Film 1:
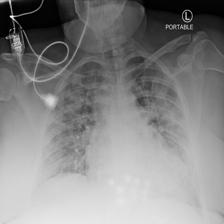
Chest X-ray, frontal view.
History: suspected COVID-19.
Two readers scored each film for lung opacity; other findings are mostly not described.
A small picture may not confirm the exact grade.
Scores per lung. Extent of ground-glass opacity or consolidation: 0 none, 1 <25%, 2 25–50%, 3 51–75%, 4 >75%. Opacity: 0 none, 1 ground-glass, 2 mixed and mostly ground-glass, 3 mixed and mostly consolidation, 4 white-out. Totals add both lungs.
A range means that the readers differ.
Right lung extent 4, opacity 3; left lung extent 4, opacity 3. Mean totals: extent 8 of 8, opacity 6 of 8.
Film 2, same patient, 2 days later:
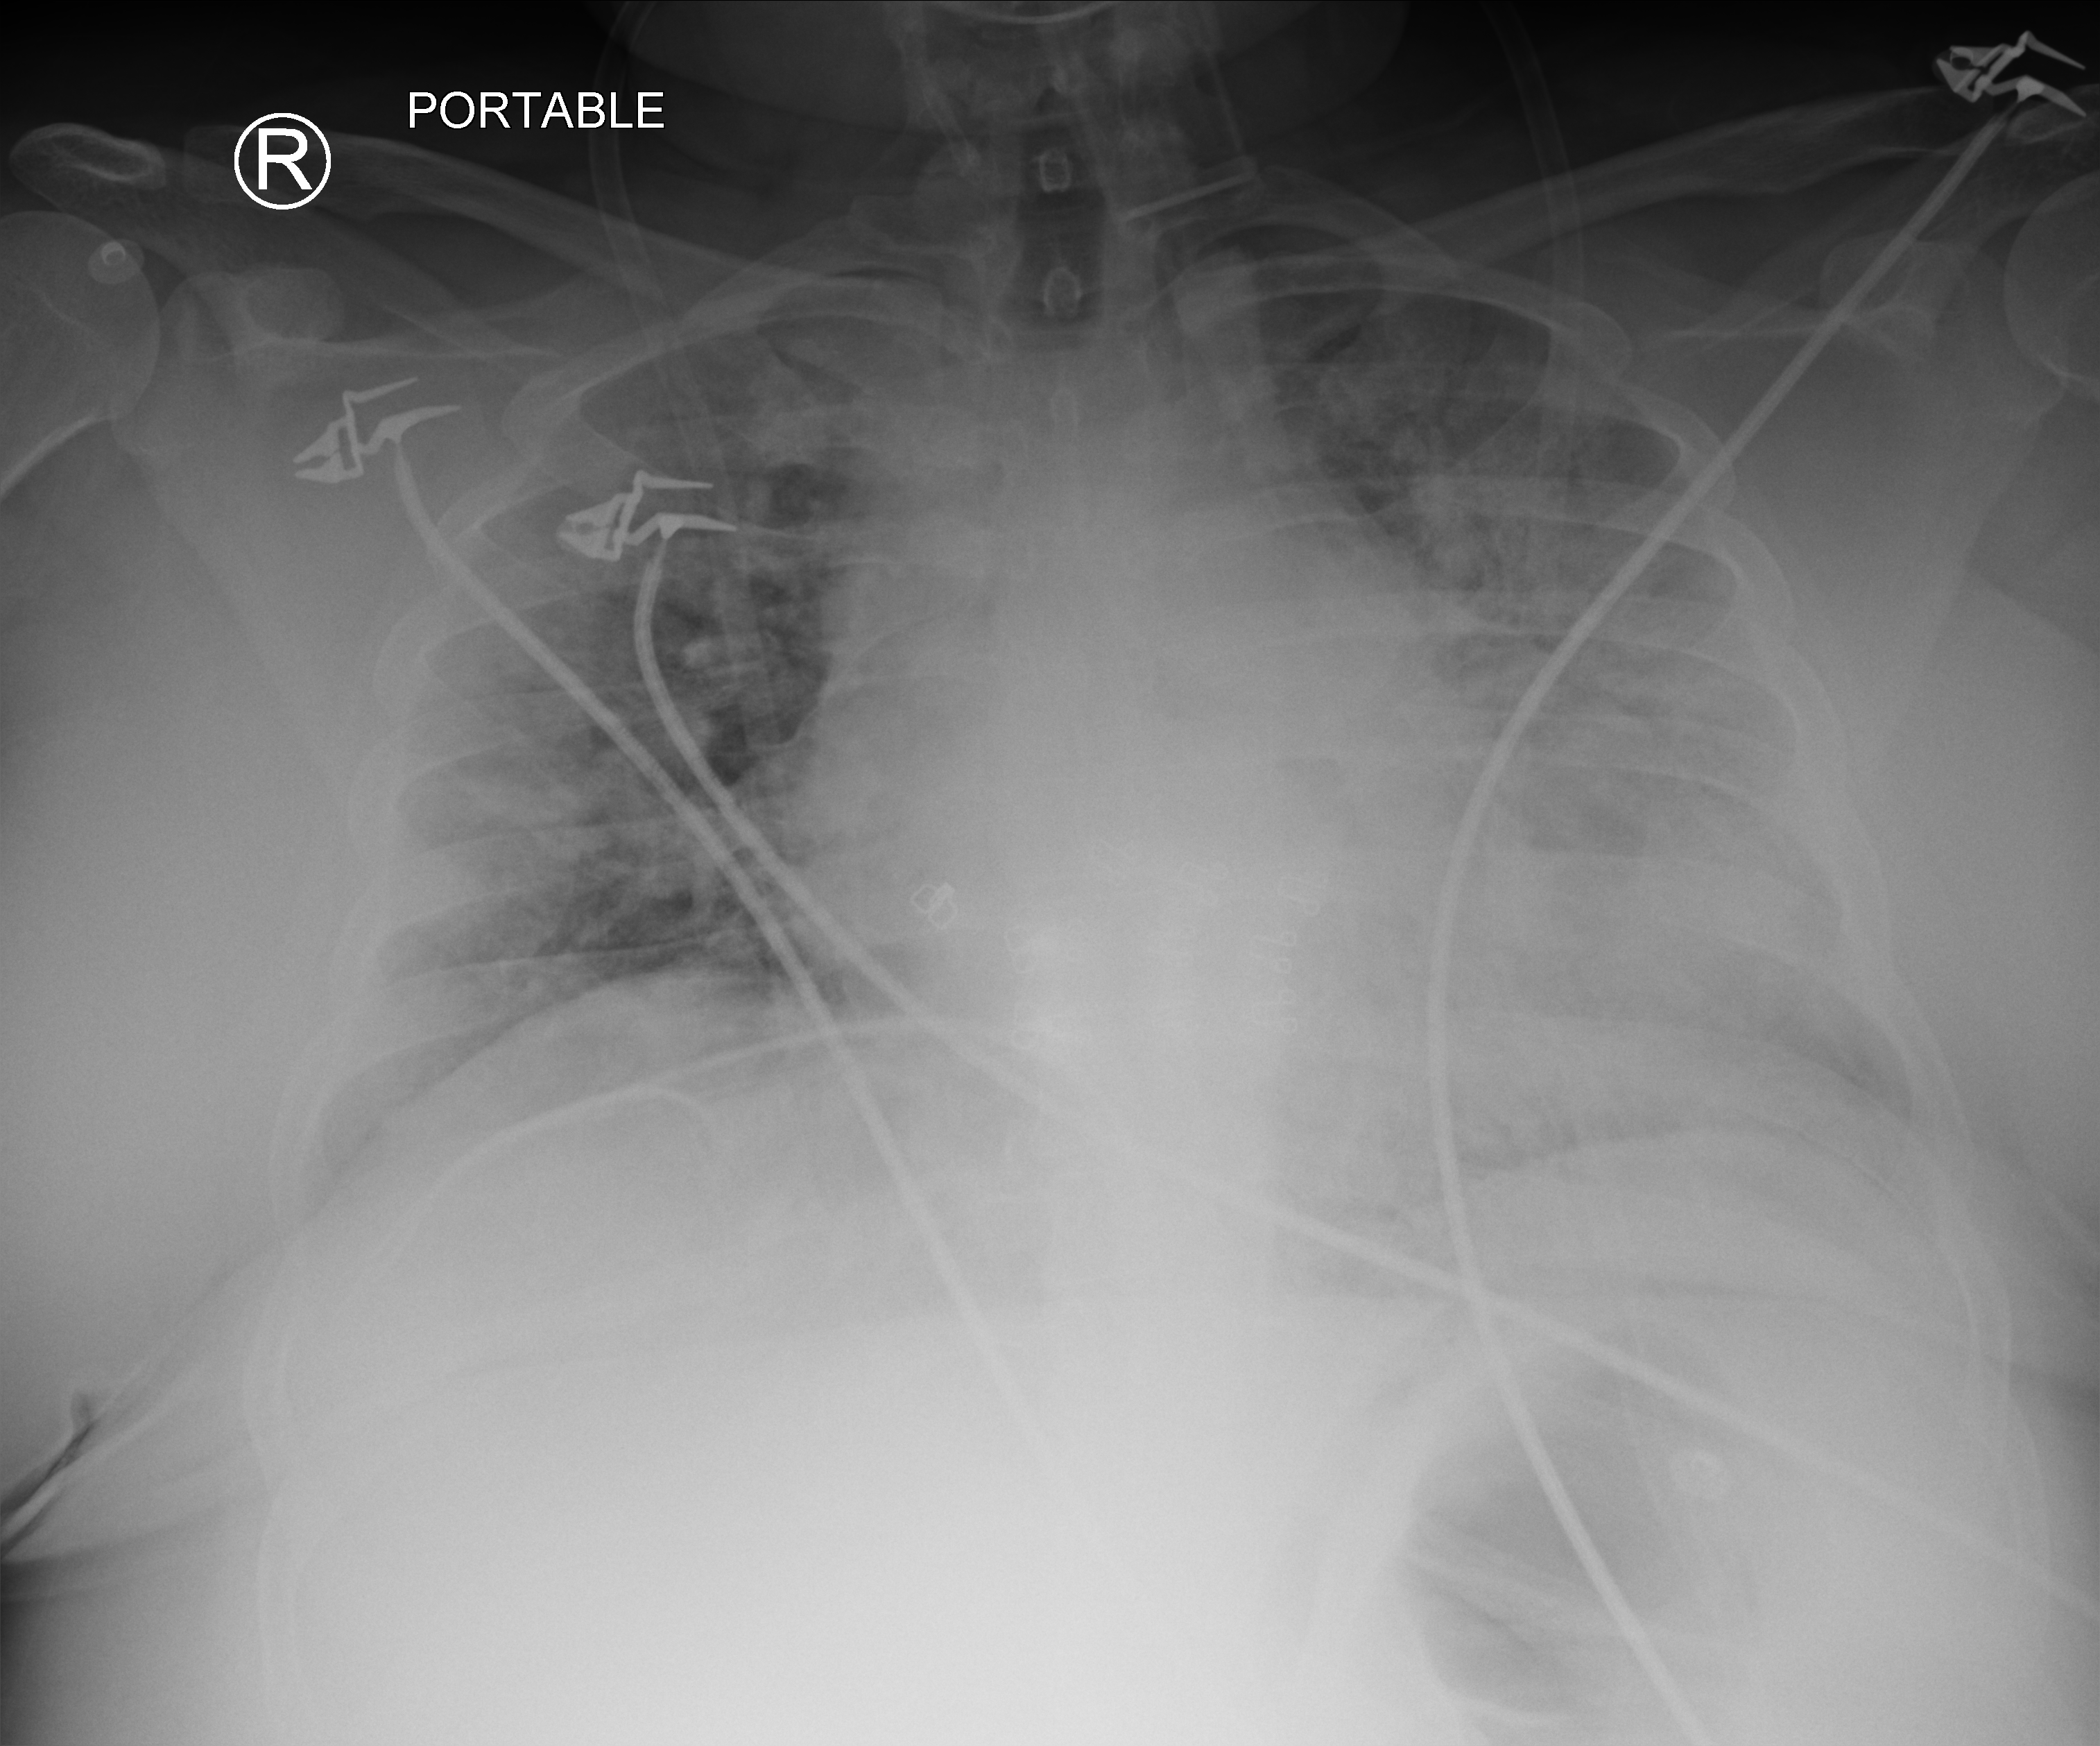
Right lung extent 4, opacity 2–3; left lung extent 4, opacity 3. Mean totals: extent 8 of 8, opacity 5.5 of 8.
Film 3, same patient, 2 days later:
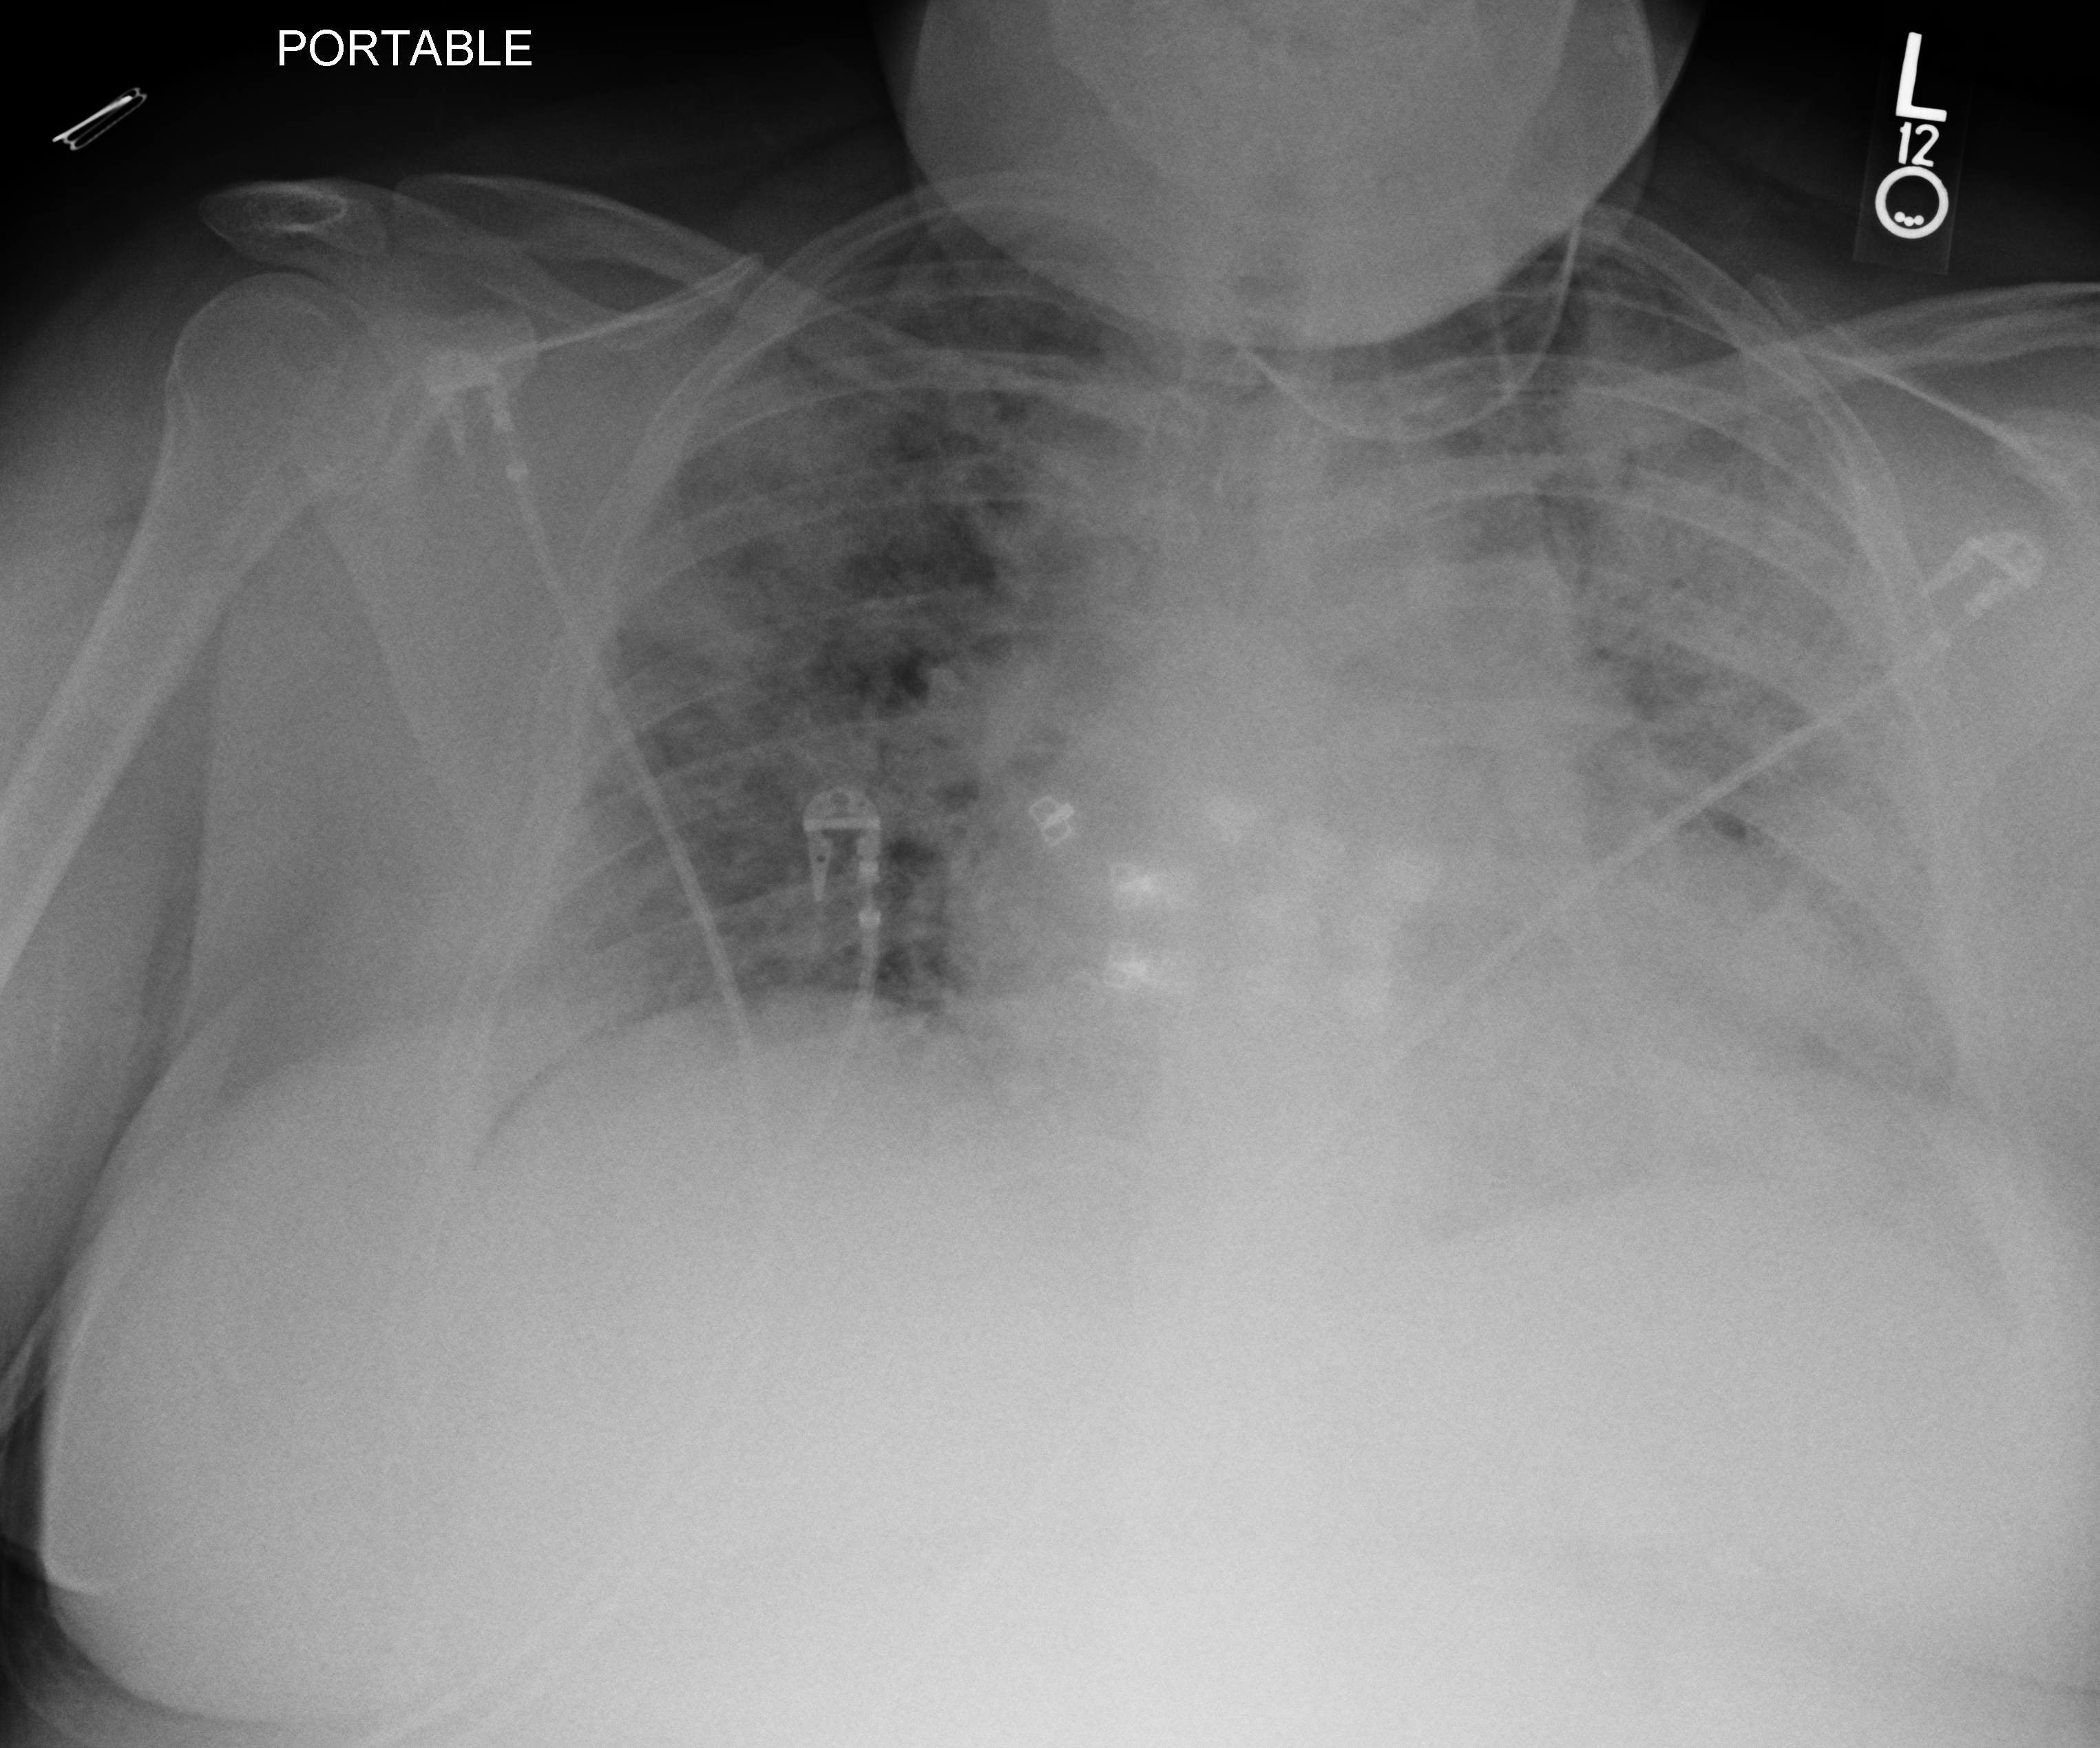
Right lung extent 4, opacity 3; left lung extent 4, opacity 3. Mean totals: extent 8 of 8, opacity 6 of 8.
Mean total extent is 8 of 8 on both the first and the last film.